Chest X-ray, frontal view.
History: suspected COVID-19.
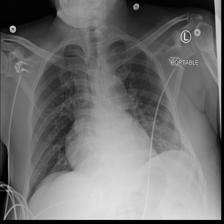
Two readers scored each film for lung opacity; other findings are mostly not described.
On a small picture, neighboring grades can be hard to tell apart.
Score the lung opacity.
Right lung: clear. Left lung: ground-glass opacity, involving up to 50% (readers differ).